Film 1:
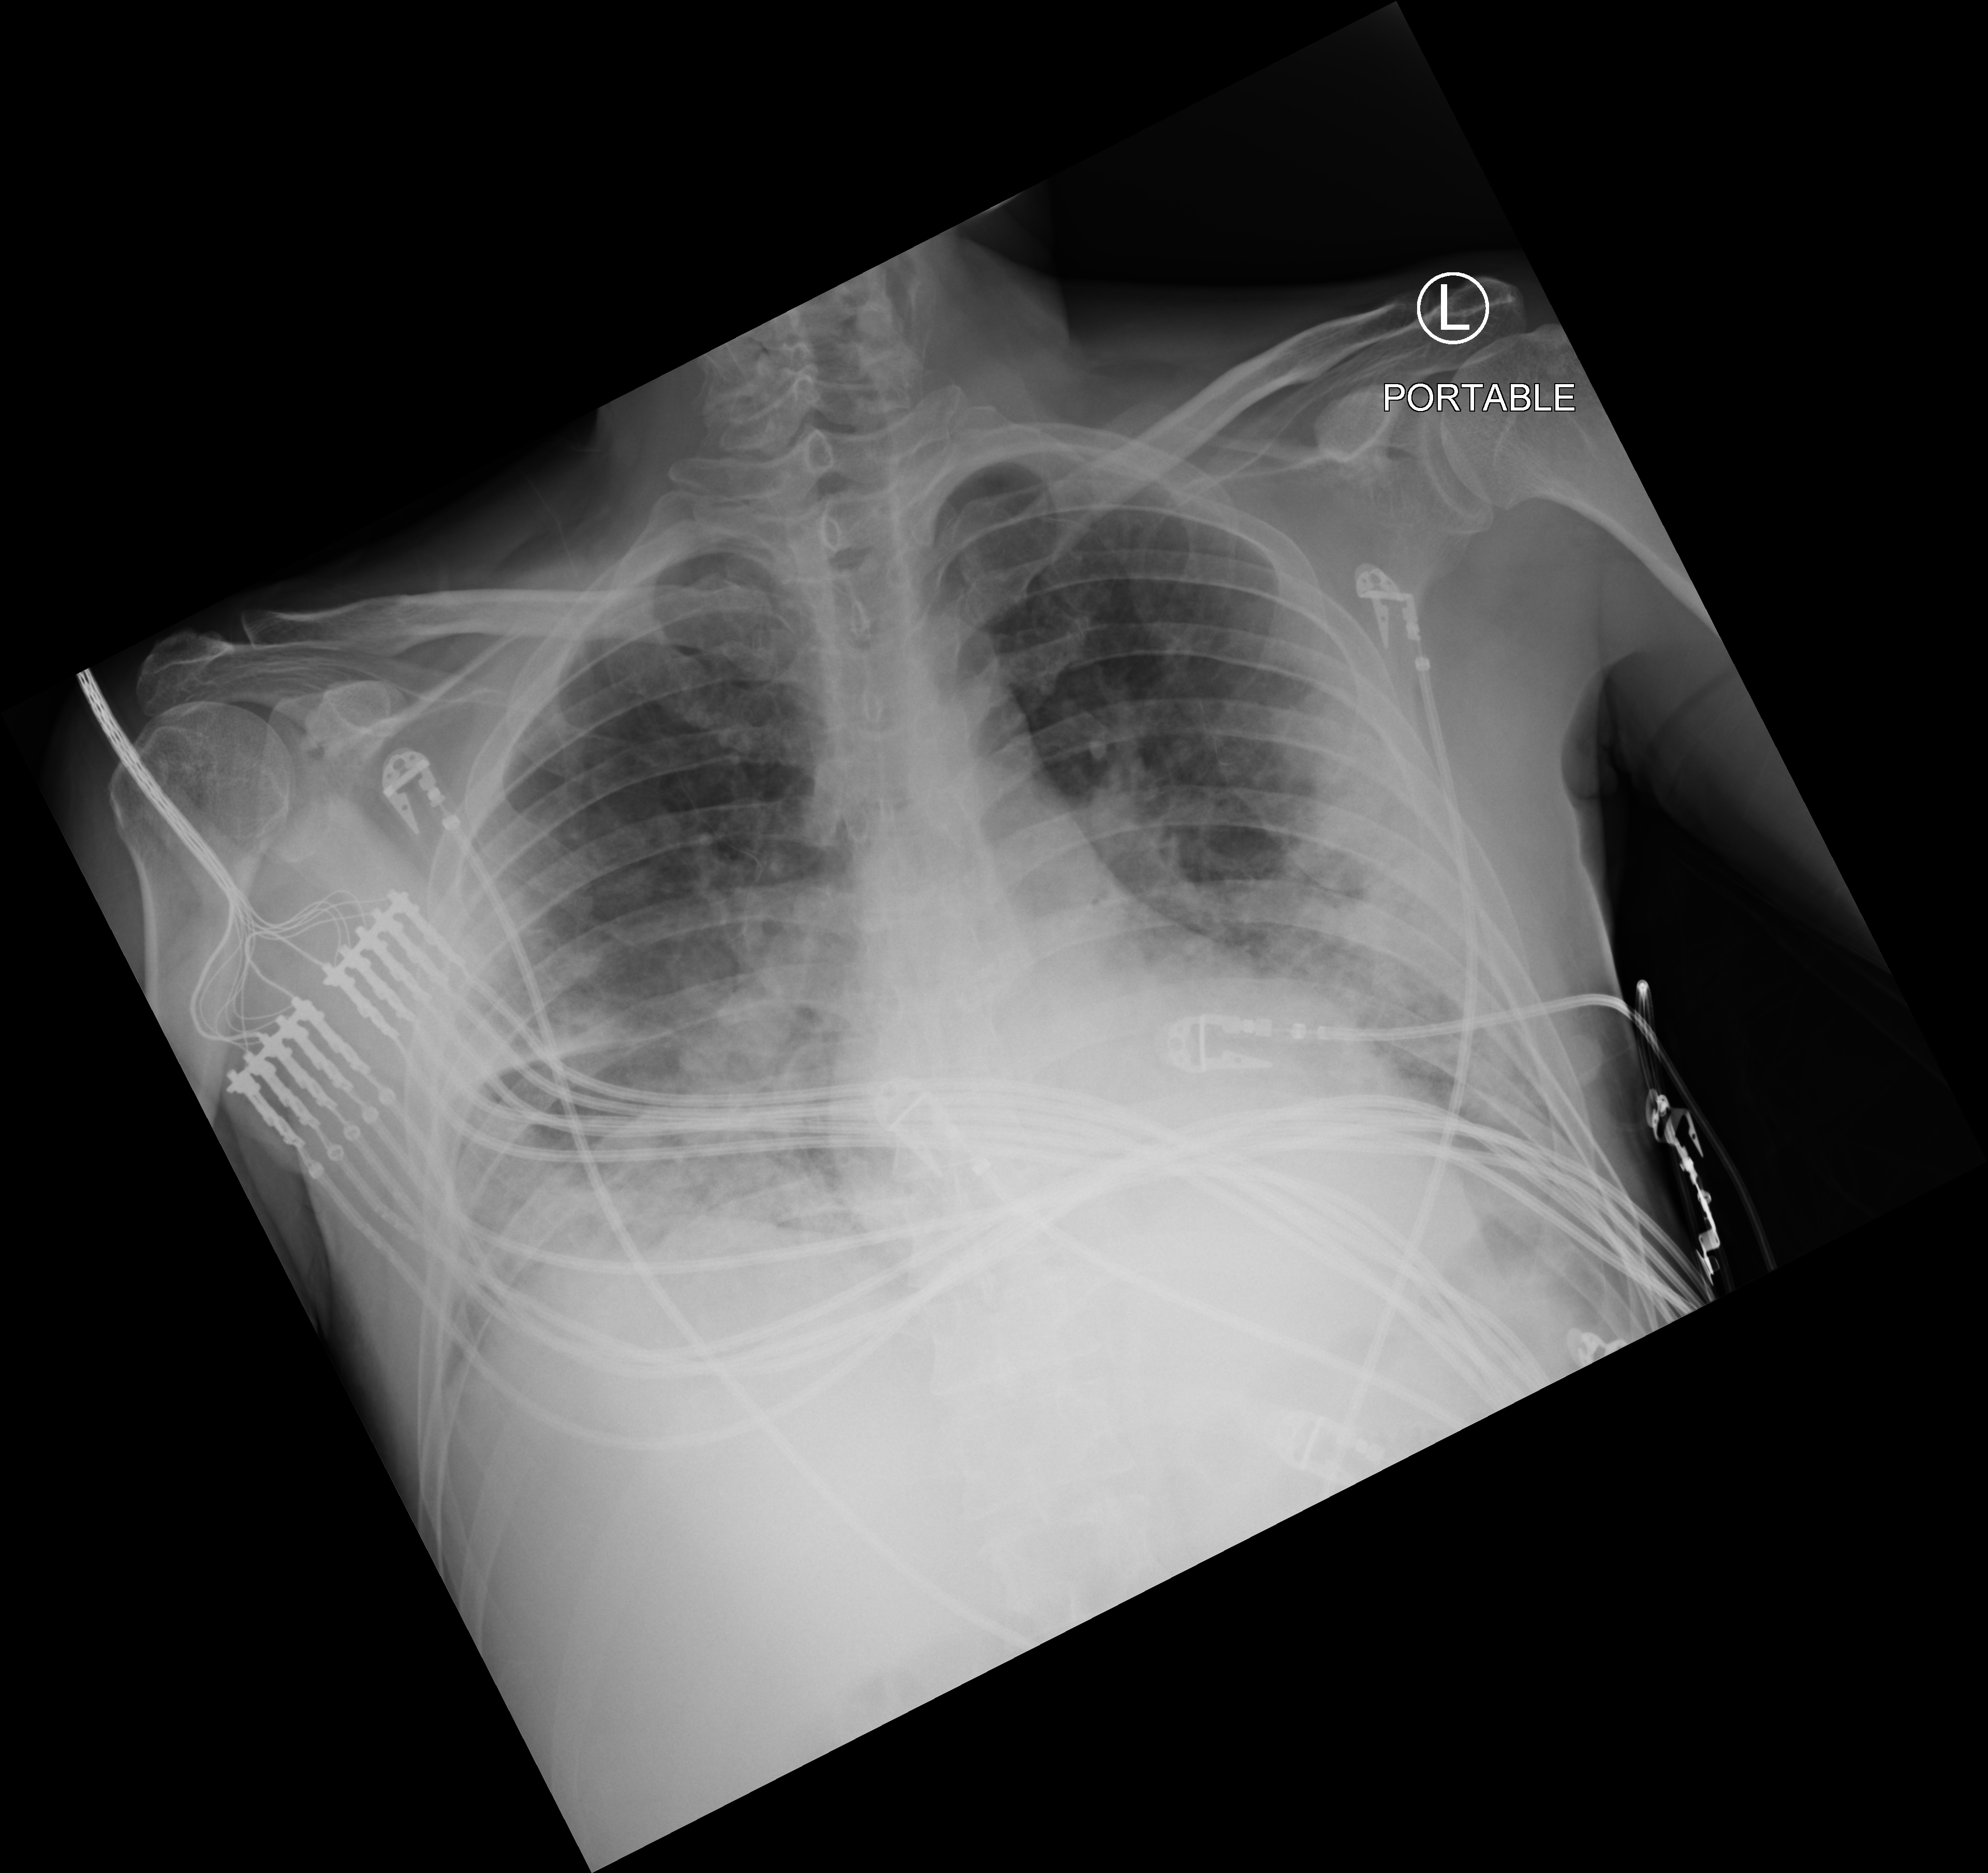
Frontal chest radiograph.
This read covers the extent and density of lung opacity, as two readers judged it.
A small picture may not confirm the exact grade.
Right lung: one reader saw mixed opacity, mostly ground-glass, involving 25–50%; the other saw ground-glass opacity, involving under 25%. Left lung: mixed opacity, mostly ground-glass, involving 25–50%.
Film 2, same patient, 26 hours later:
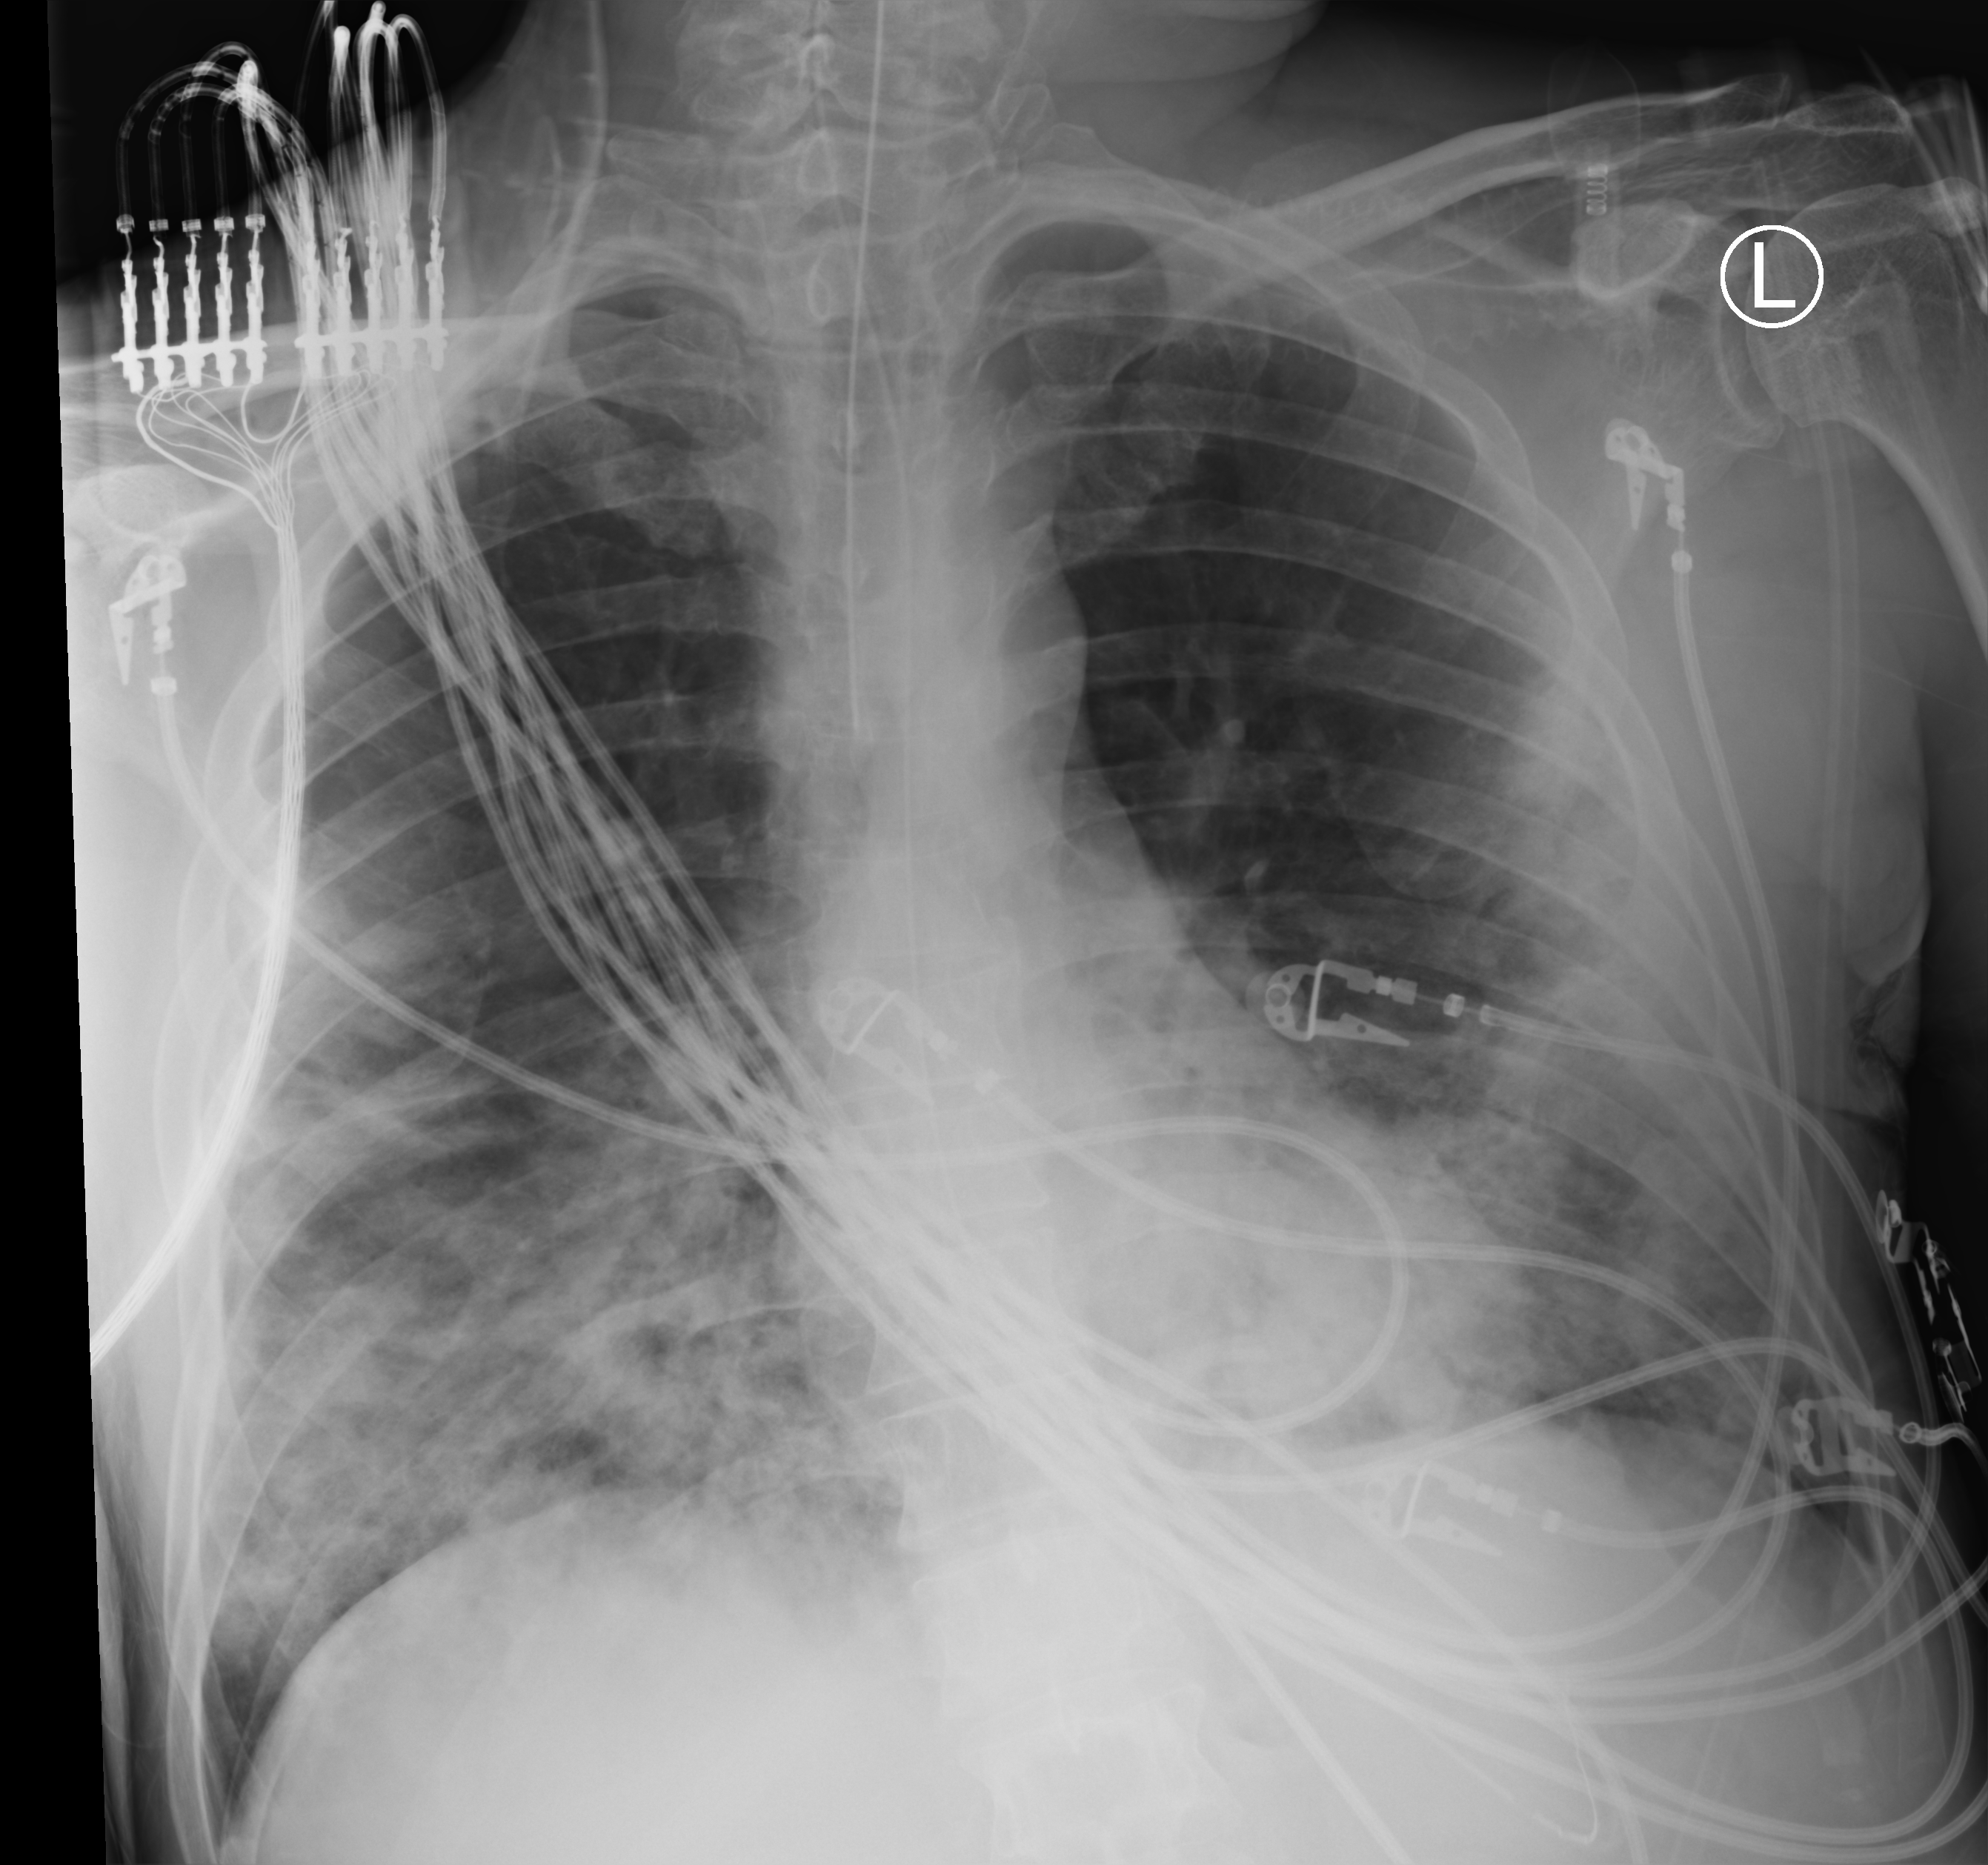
Right lung: mixed opacity, mostly ground-glass, involving 25–50%. Left lung: mixed opacity, mostly ground-glass, involving 25–50%.
From the first film to the last, mean total extent rose from 3.5 to 4 of 8.